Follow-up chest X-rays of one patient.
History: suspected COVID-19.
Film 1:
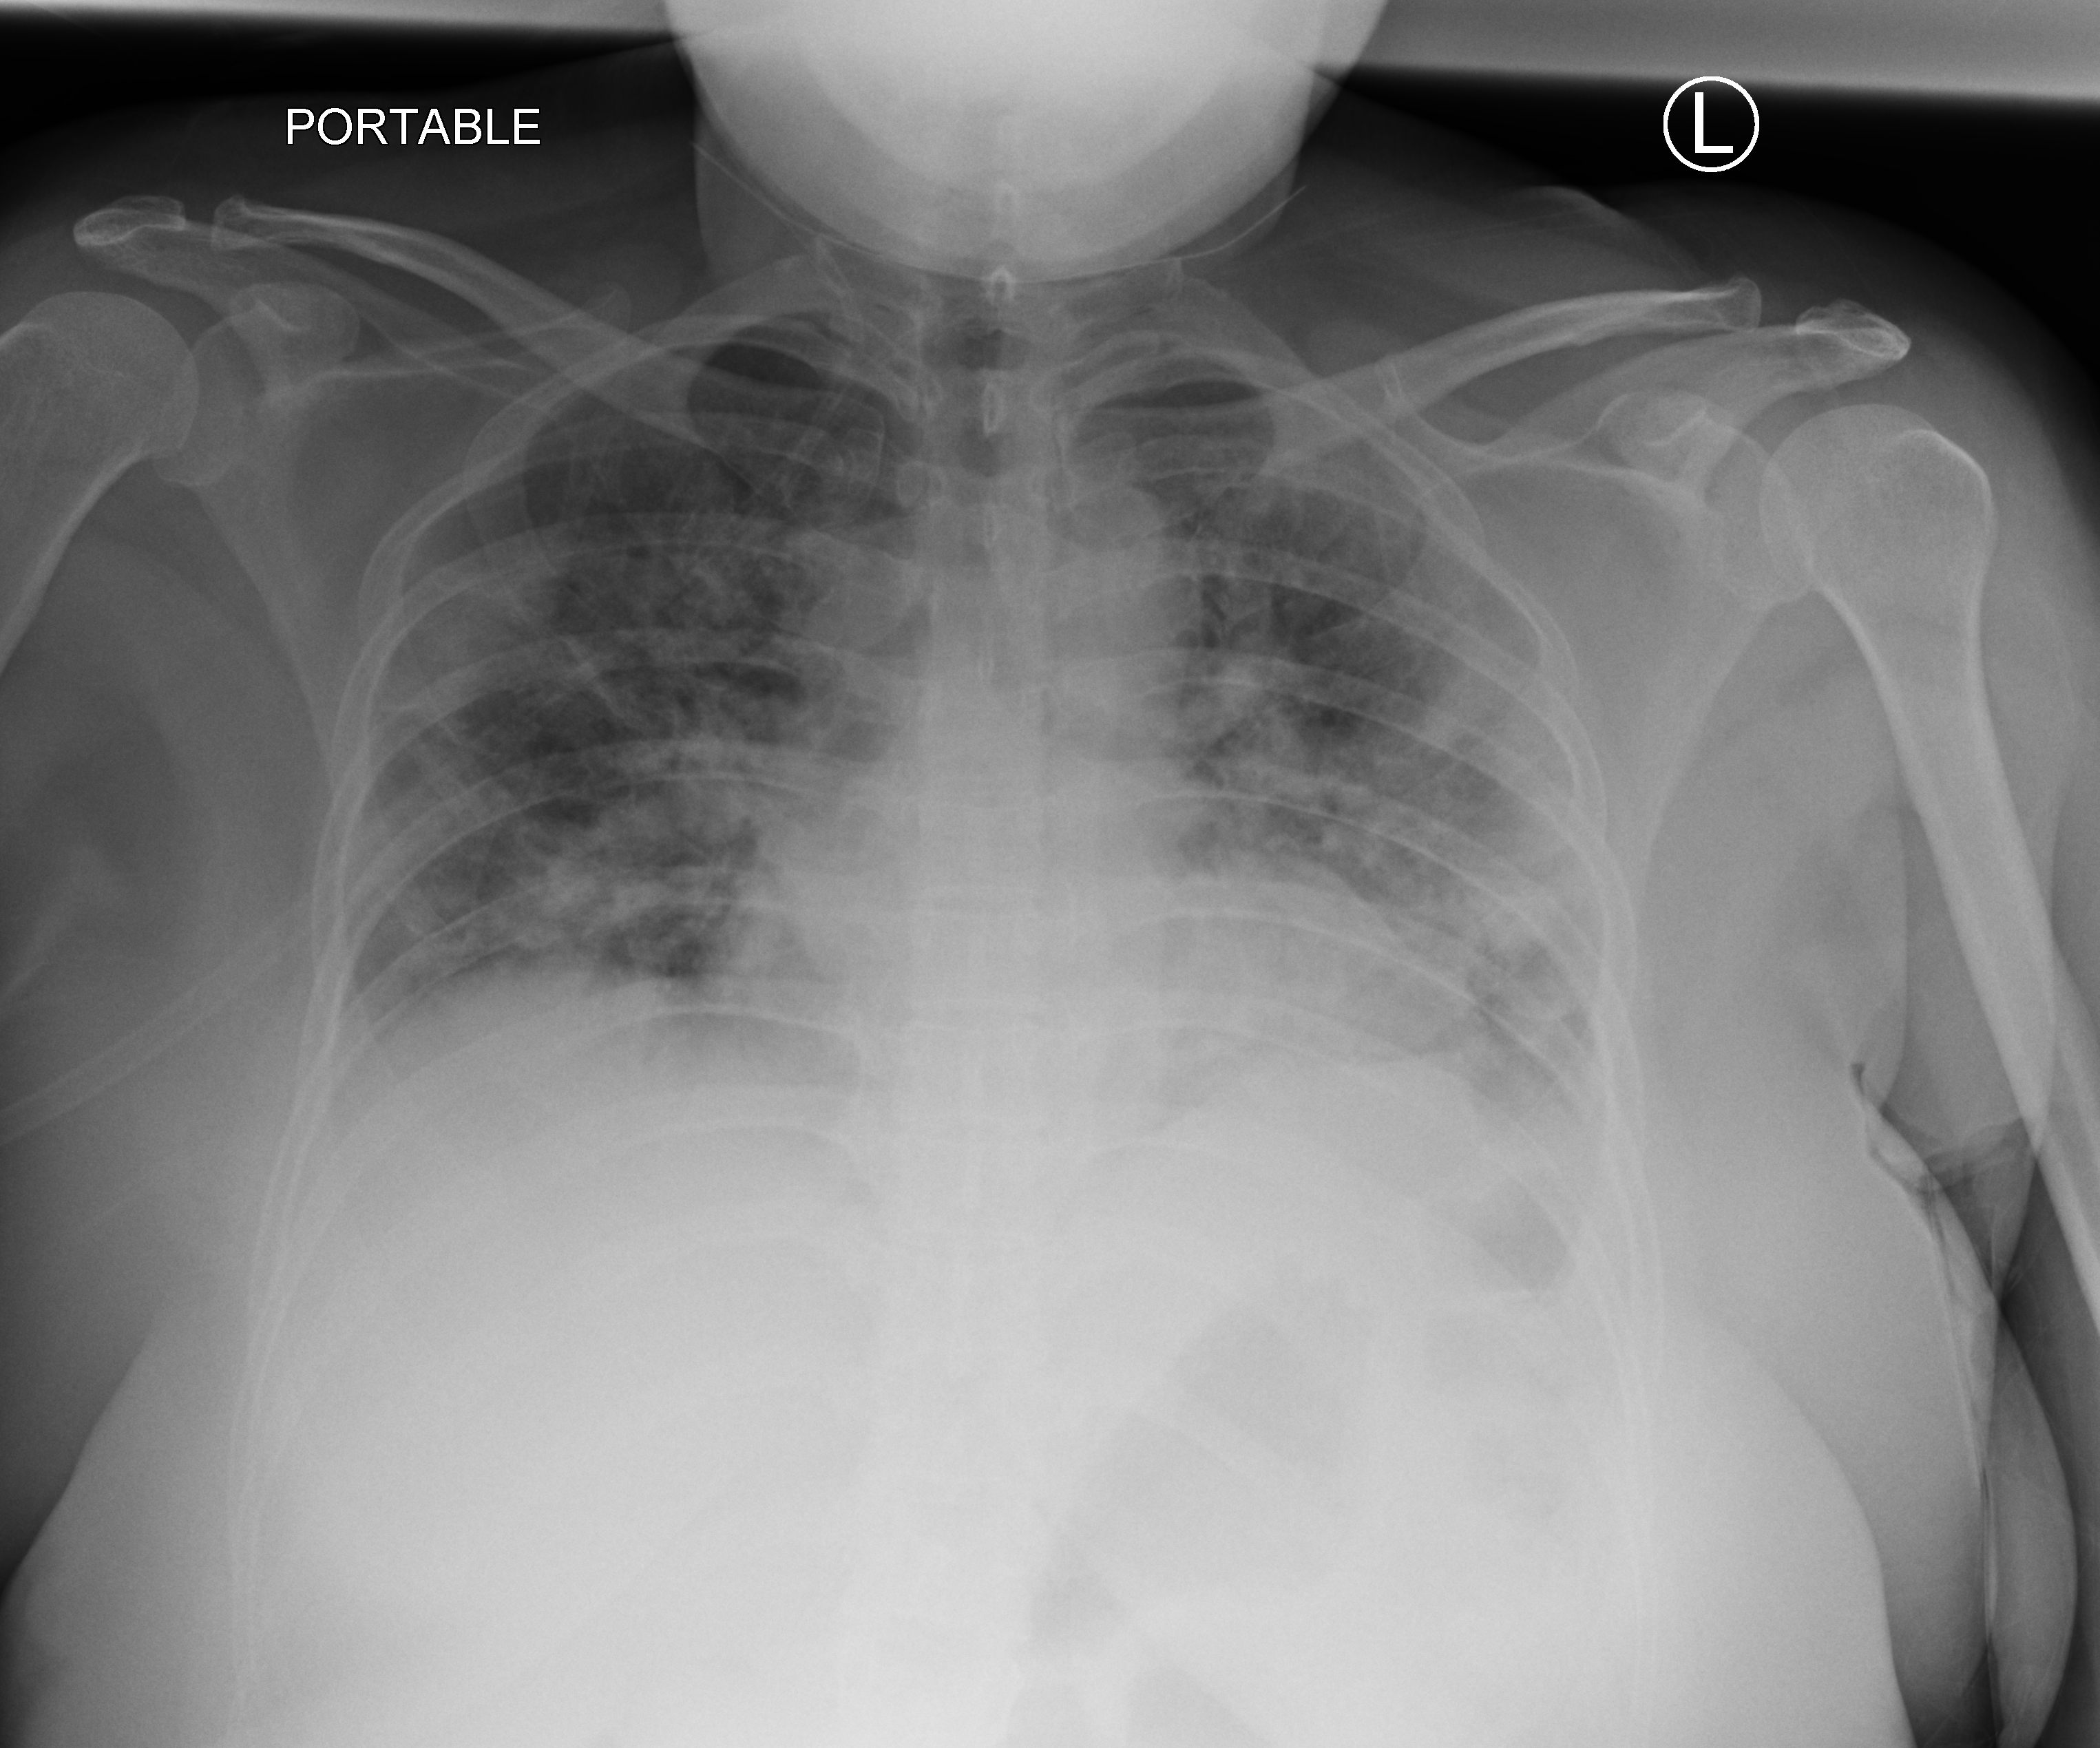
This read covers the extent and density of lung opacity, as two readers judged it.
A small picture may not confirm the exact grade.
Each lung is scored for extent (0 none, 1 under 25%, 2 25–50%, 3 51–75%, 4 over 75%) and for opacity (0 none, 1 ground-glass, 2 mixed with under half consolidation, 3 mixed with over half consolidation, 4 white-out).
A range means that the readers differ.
Right lung extent 3, opacity 2; left lung extent 3, opacity 2. Mean totals: extent 6 of 8, opacity 4 of 8.
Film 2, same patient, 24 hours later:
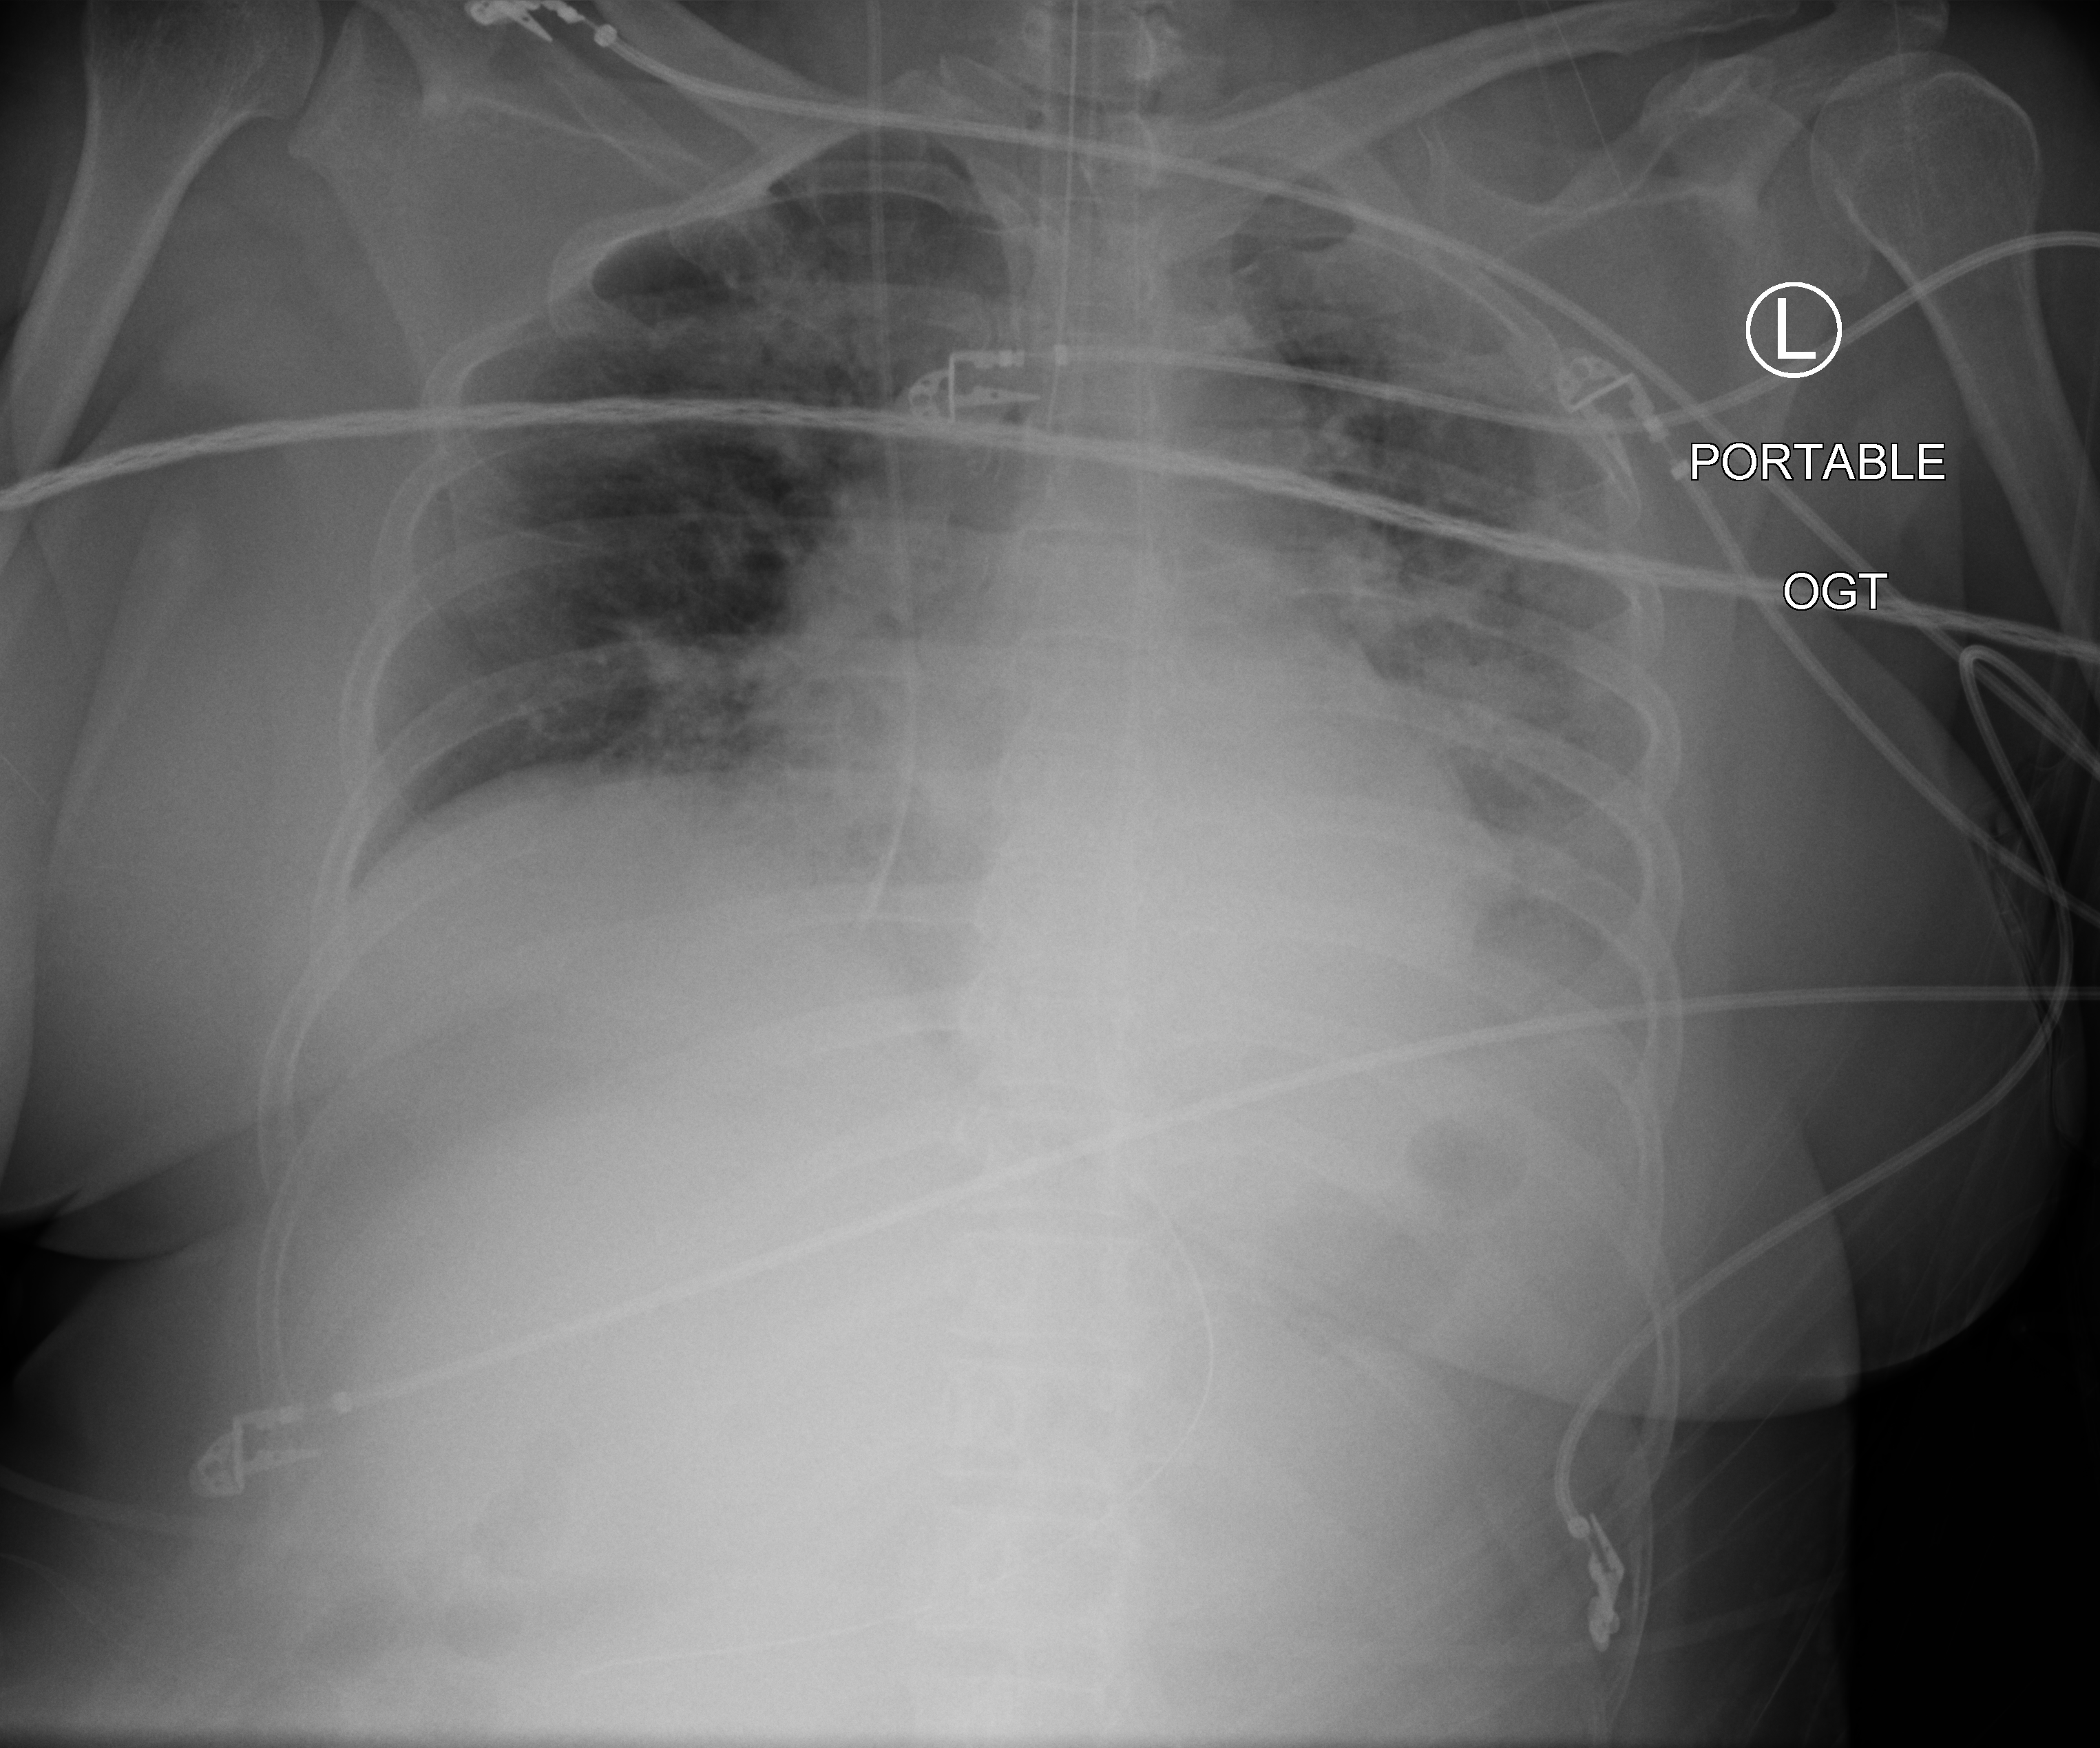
Right lung extent 1–2, opacity 1; left lung extent 2–4, opacity 1–2. Mean totals: extent 4.5 of 8, opacity 2.5 of 8.
From the first film to the last, mean total extent fell from 6 to 4.5 of 8.